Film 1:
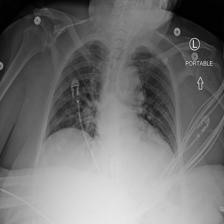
Frontal chest radiograph.
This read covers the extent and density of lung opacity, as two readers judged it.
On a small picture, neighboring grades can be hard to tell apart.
Right lung: one reader saw mixed opacity, mostly ground-glass, involving under 25%; the other saw ground-glass opacity, involving under 25%. Left lung: one reader saw mixed opacity, mostly ground-glass, involving under 25%; the other saw ground-glass opacity, involving under 25%.
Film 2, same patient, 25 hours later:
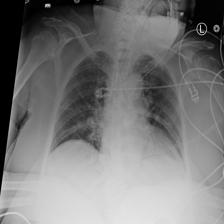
Right lung: one reader saw mixed opacity, mostly ground-glass, involving under 25%; the other saw ground-glass opacity, involving under 25%. Left lung: one reader saw mixed opacity, mostly ground-glass, involving under 25%; the other saw ground-glass opacity, involving under 25%.
Mean total extent is 2 of 8 on both the first and the last film.